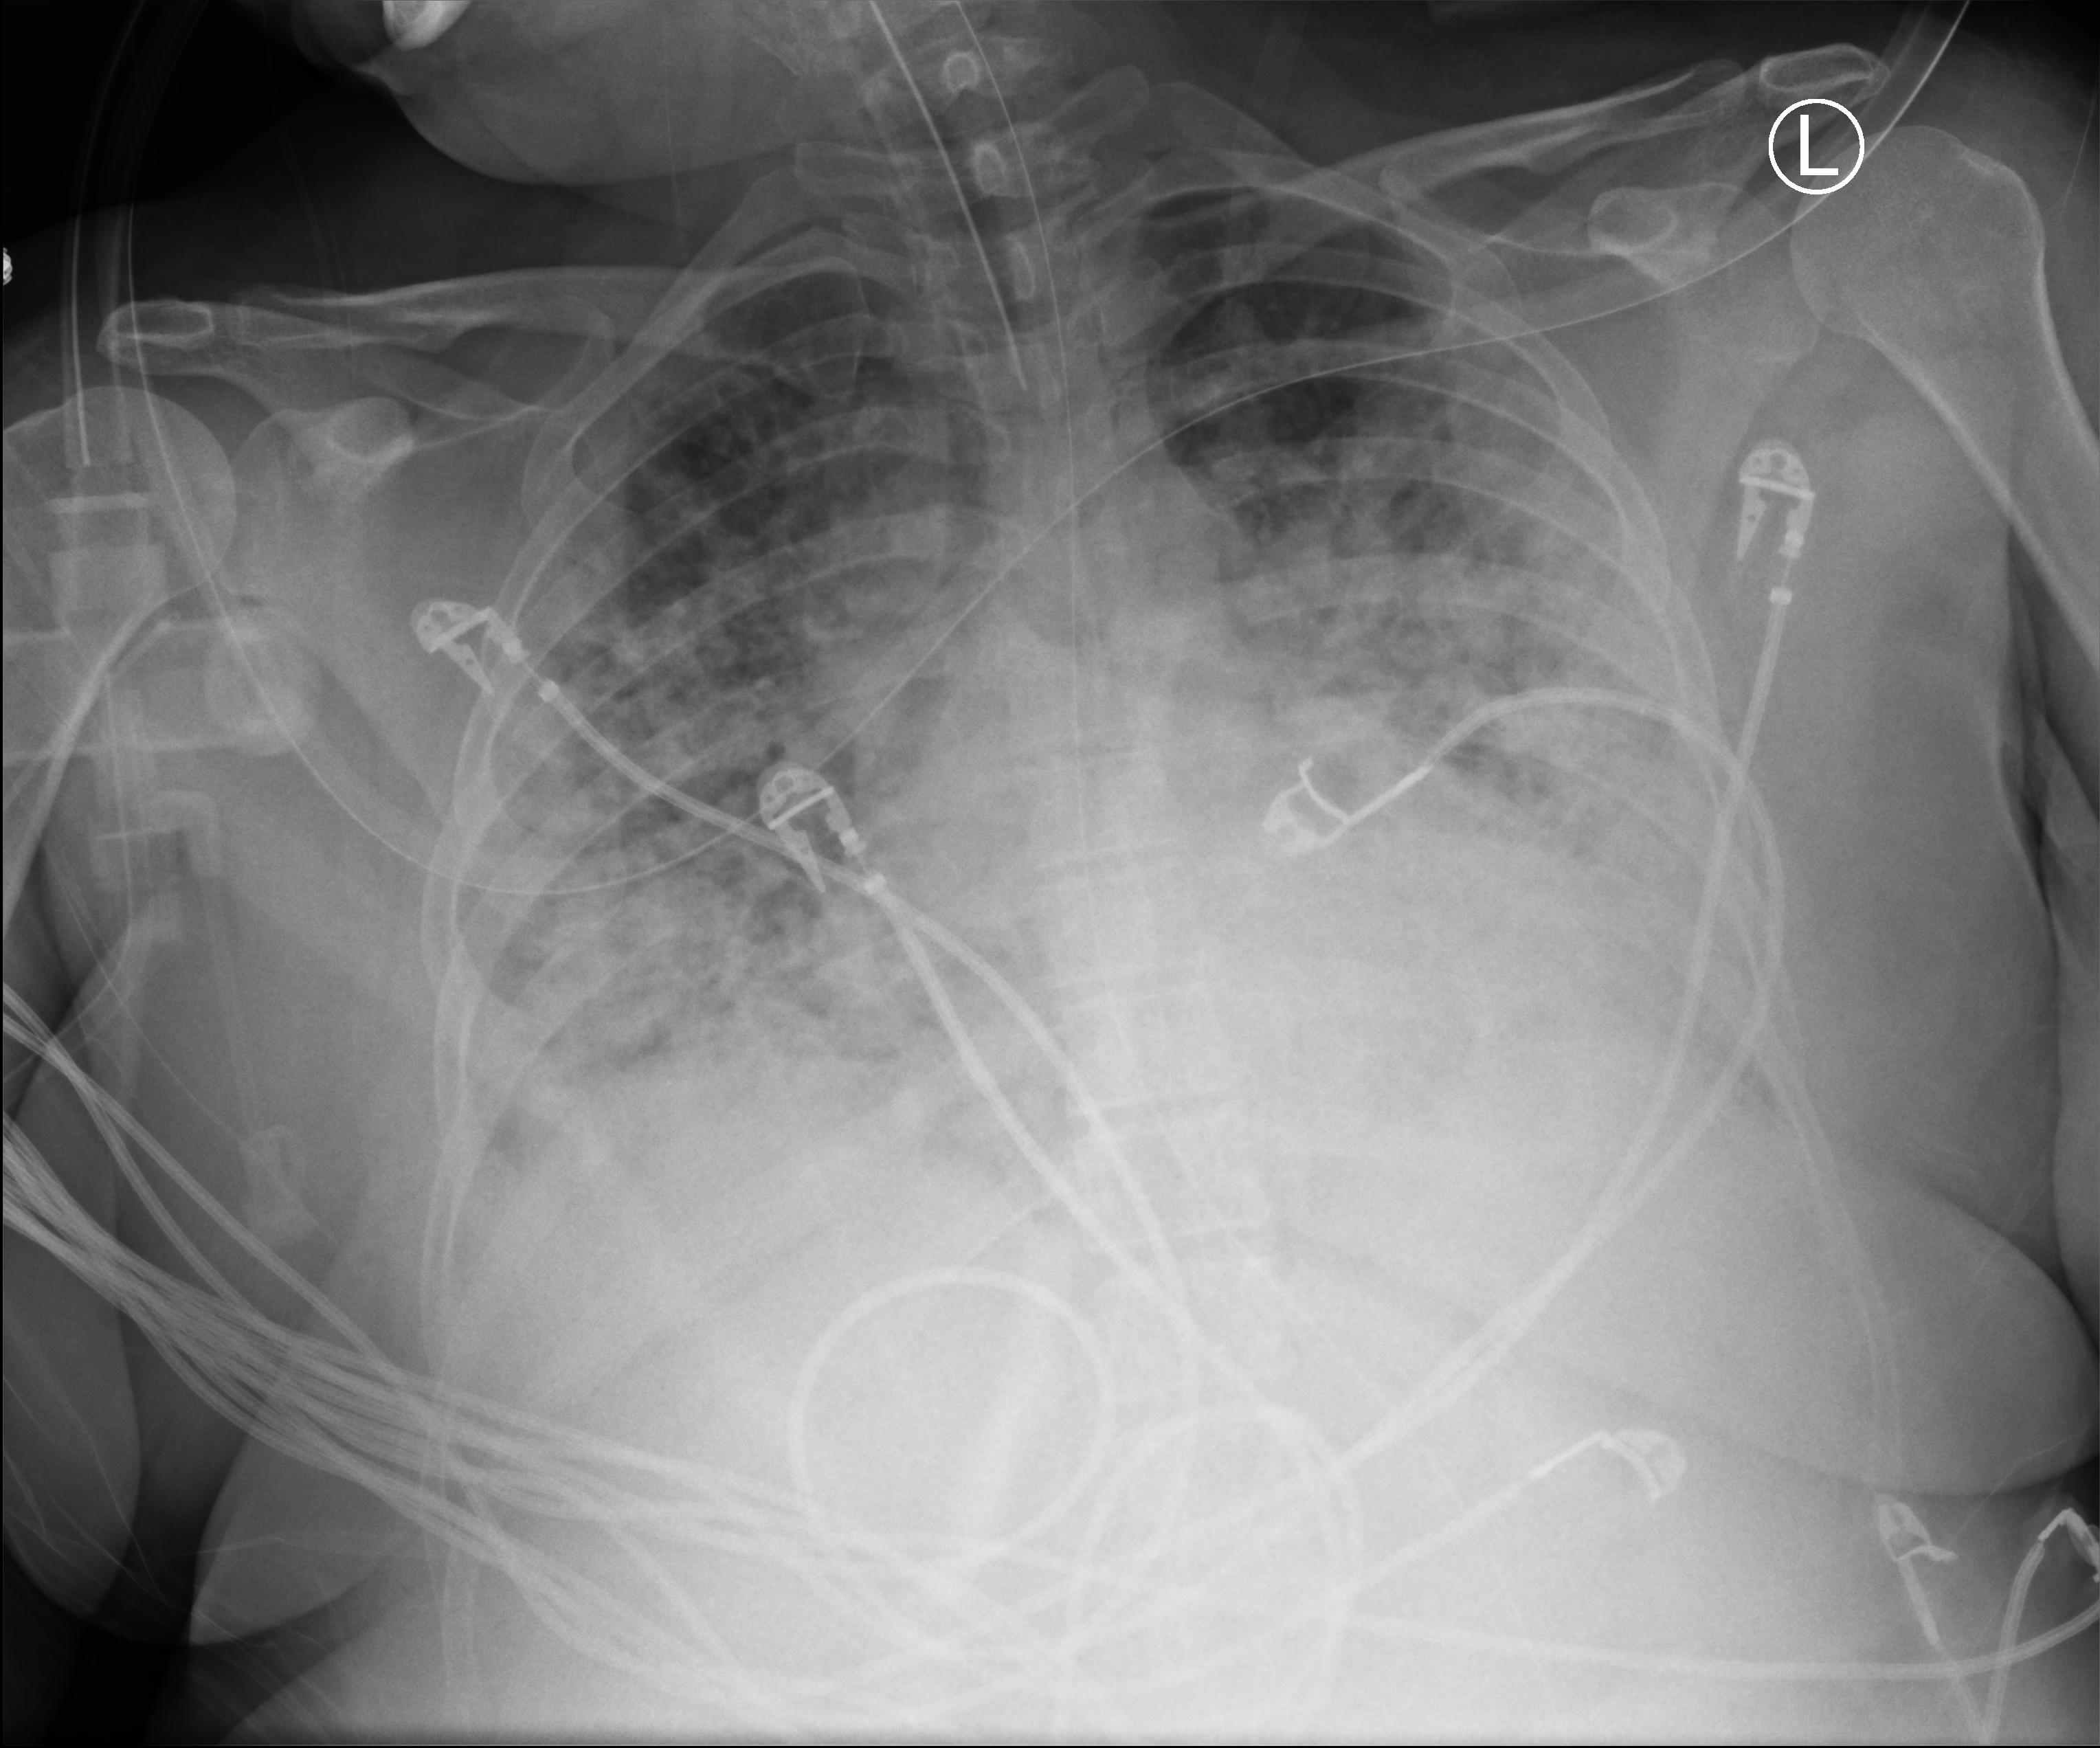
Frontal chest film.
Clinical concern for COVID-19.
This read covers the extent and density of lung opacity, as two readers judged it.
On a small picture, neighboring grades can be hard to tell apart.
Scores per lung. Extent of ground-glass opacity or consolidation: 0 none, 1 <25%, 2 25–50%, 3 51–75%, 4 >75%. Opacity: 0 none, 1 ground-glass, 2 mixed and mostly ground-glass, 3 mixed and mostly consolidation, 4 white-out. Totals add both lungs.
Reader 1: extent right 4, left 4 (total 8); opacity right 3, left 3 (total 6).
Reader 2: extent right 4, left 4 (total 8); opacity right 3, left 3 (total 6).